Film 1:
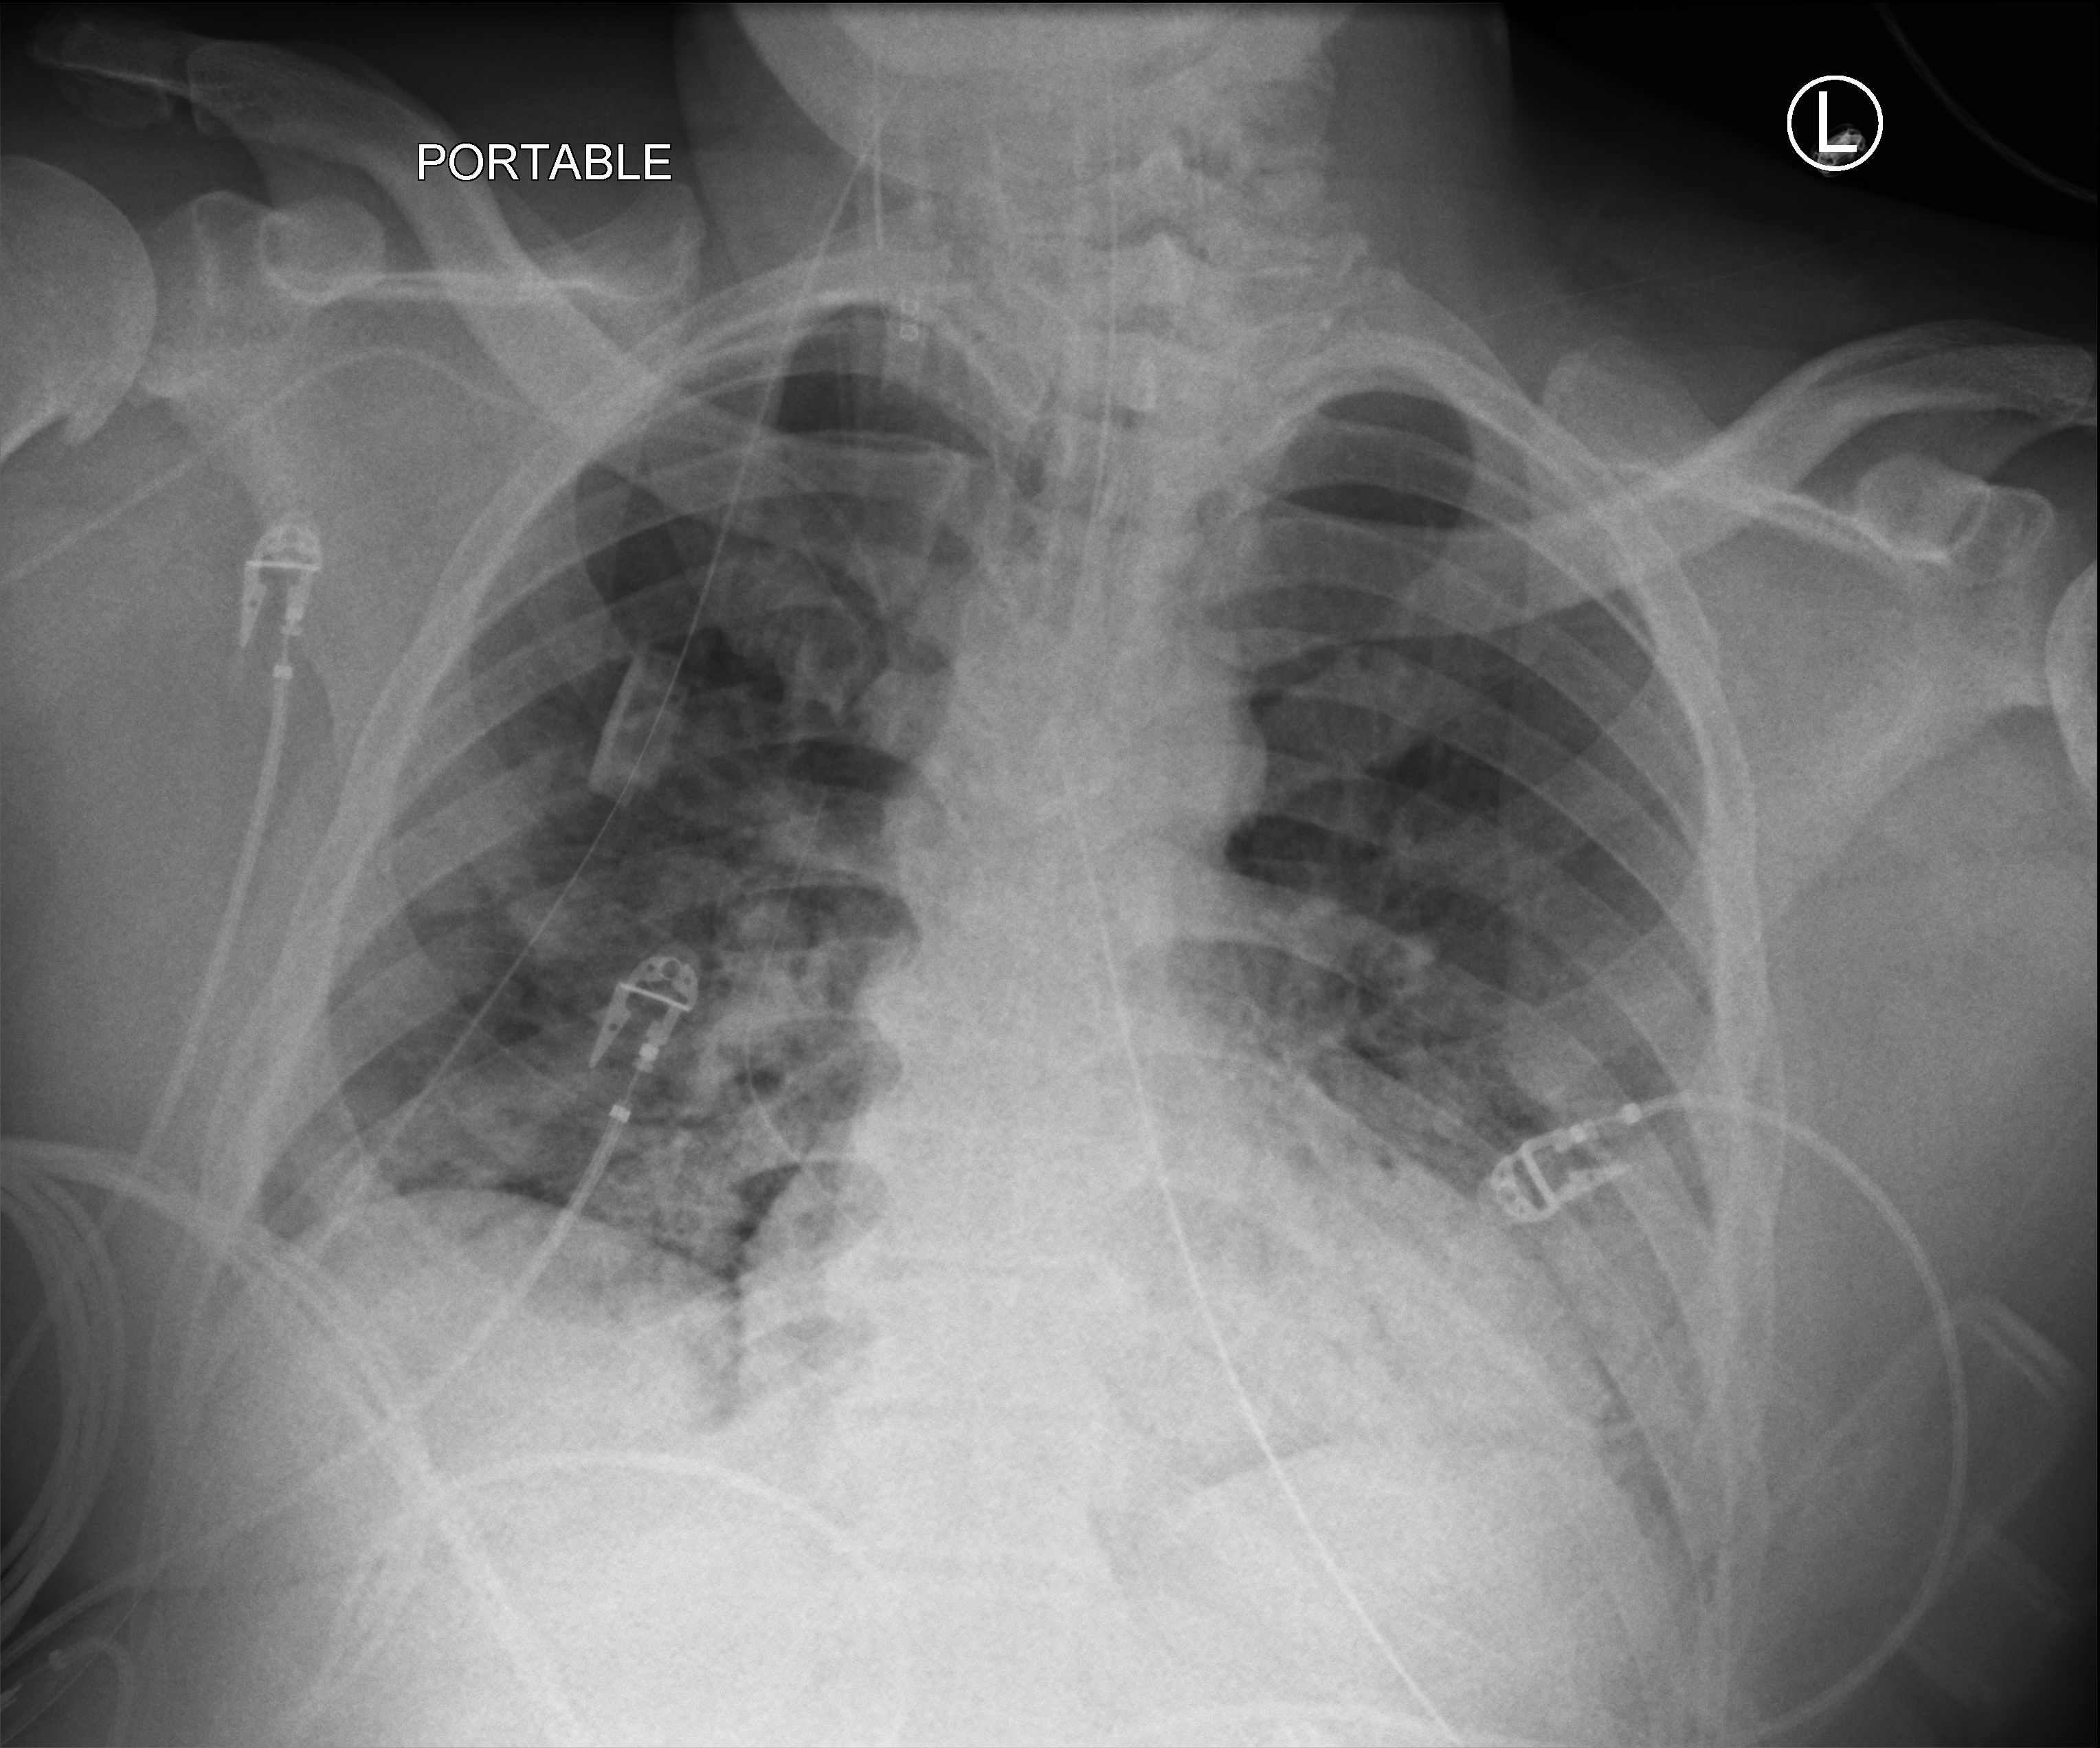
Frontal chest film.
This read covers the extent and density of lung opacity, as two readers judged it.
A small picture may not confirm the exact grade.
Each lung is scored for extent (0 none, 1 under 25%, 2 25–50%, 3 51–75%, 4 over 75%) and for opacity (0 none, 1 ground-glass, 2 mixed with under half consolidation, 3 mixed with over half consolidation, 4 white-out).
Reader 1: extent right 2, left 2 (total 4); opacity right 2, left 3 (total 5).
Reader 2: extent right 2, left 2 (total 4); opacity right 2, left 2 (total 4).
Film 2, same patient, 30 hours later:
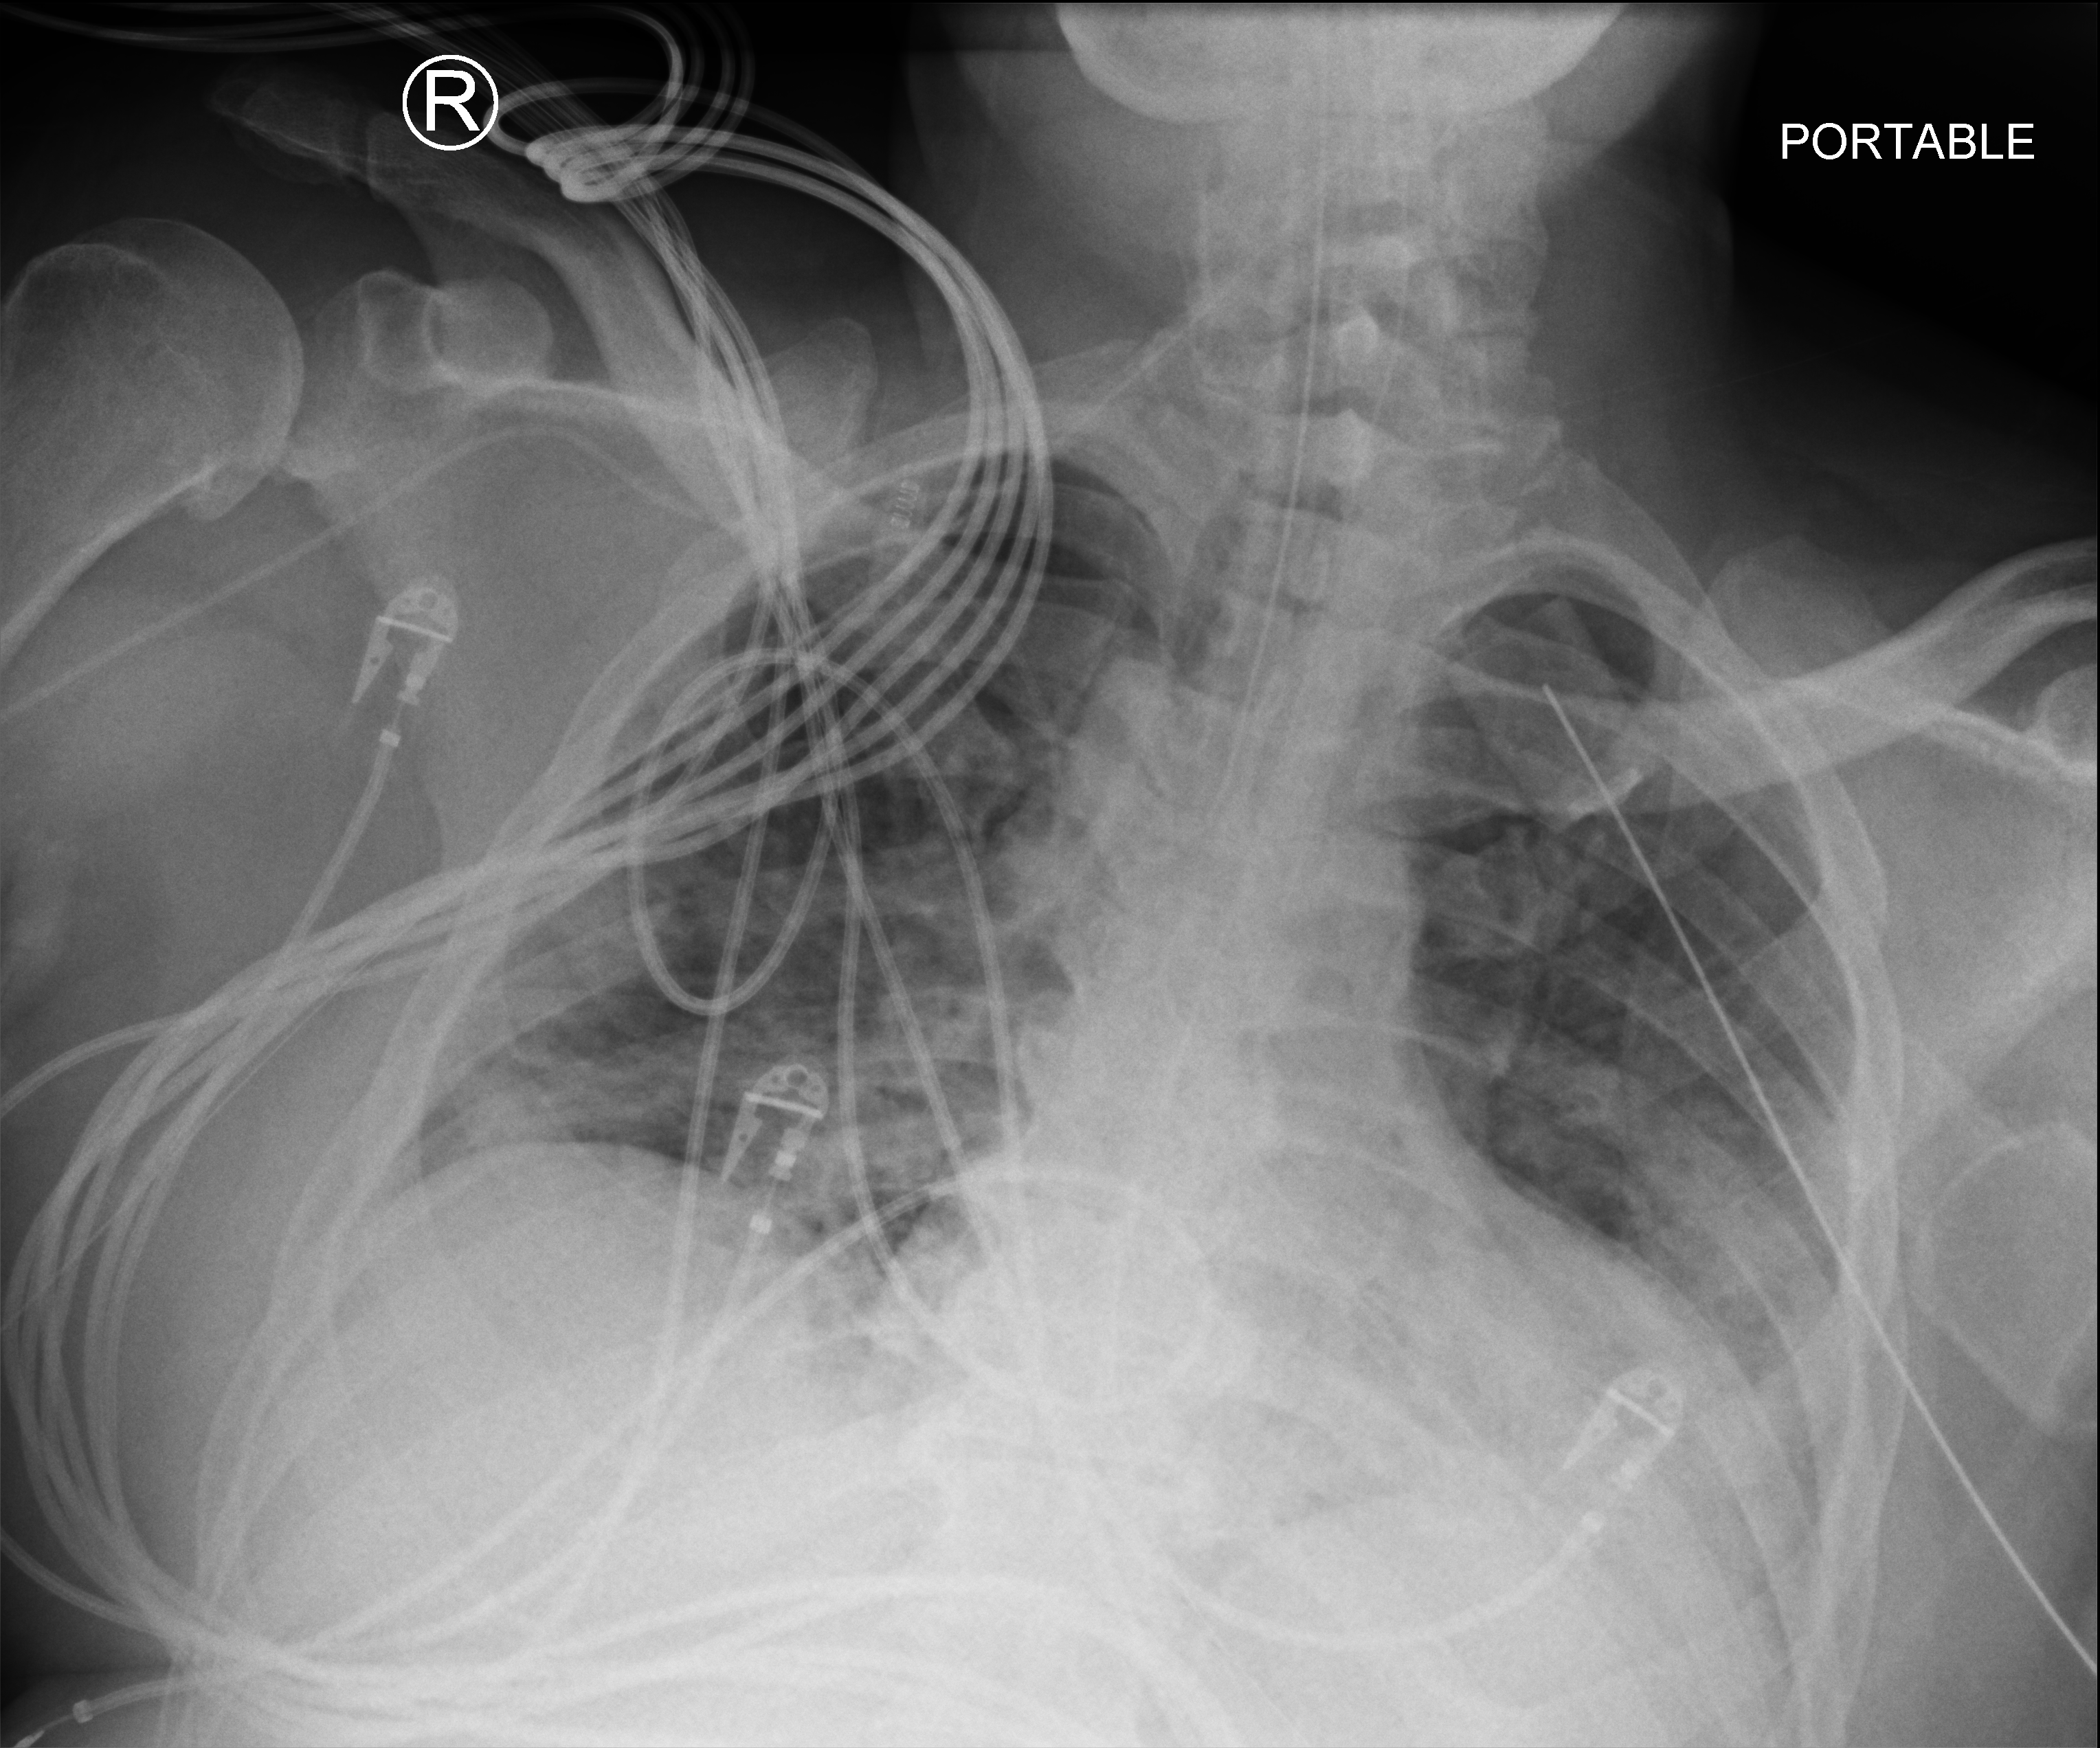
Reader 1: extent right 2, left 2 (total 4); opacity right 2, left 3 (total 5).
Reader 2: extent right 2, left 2 (total 4); opacity right 2, left 2 (total 4).
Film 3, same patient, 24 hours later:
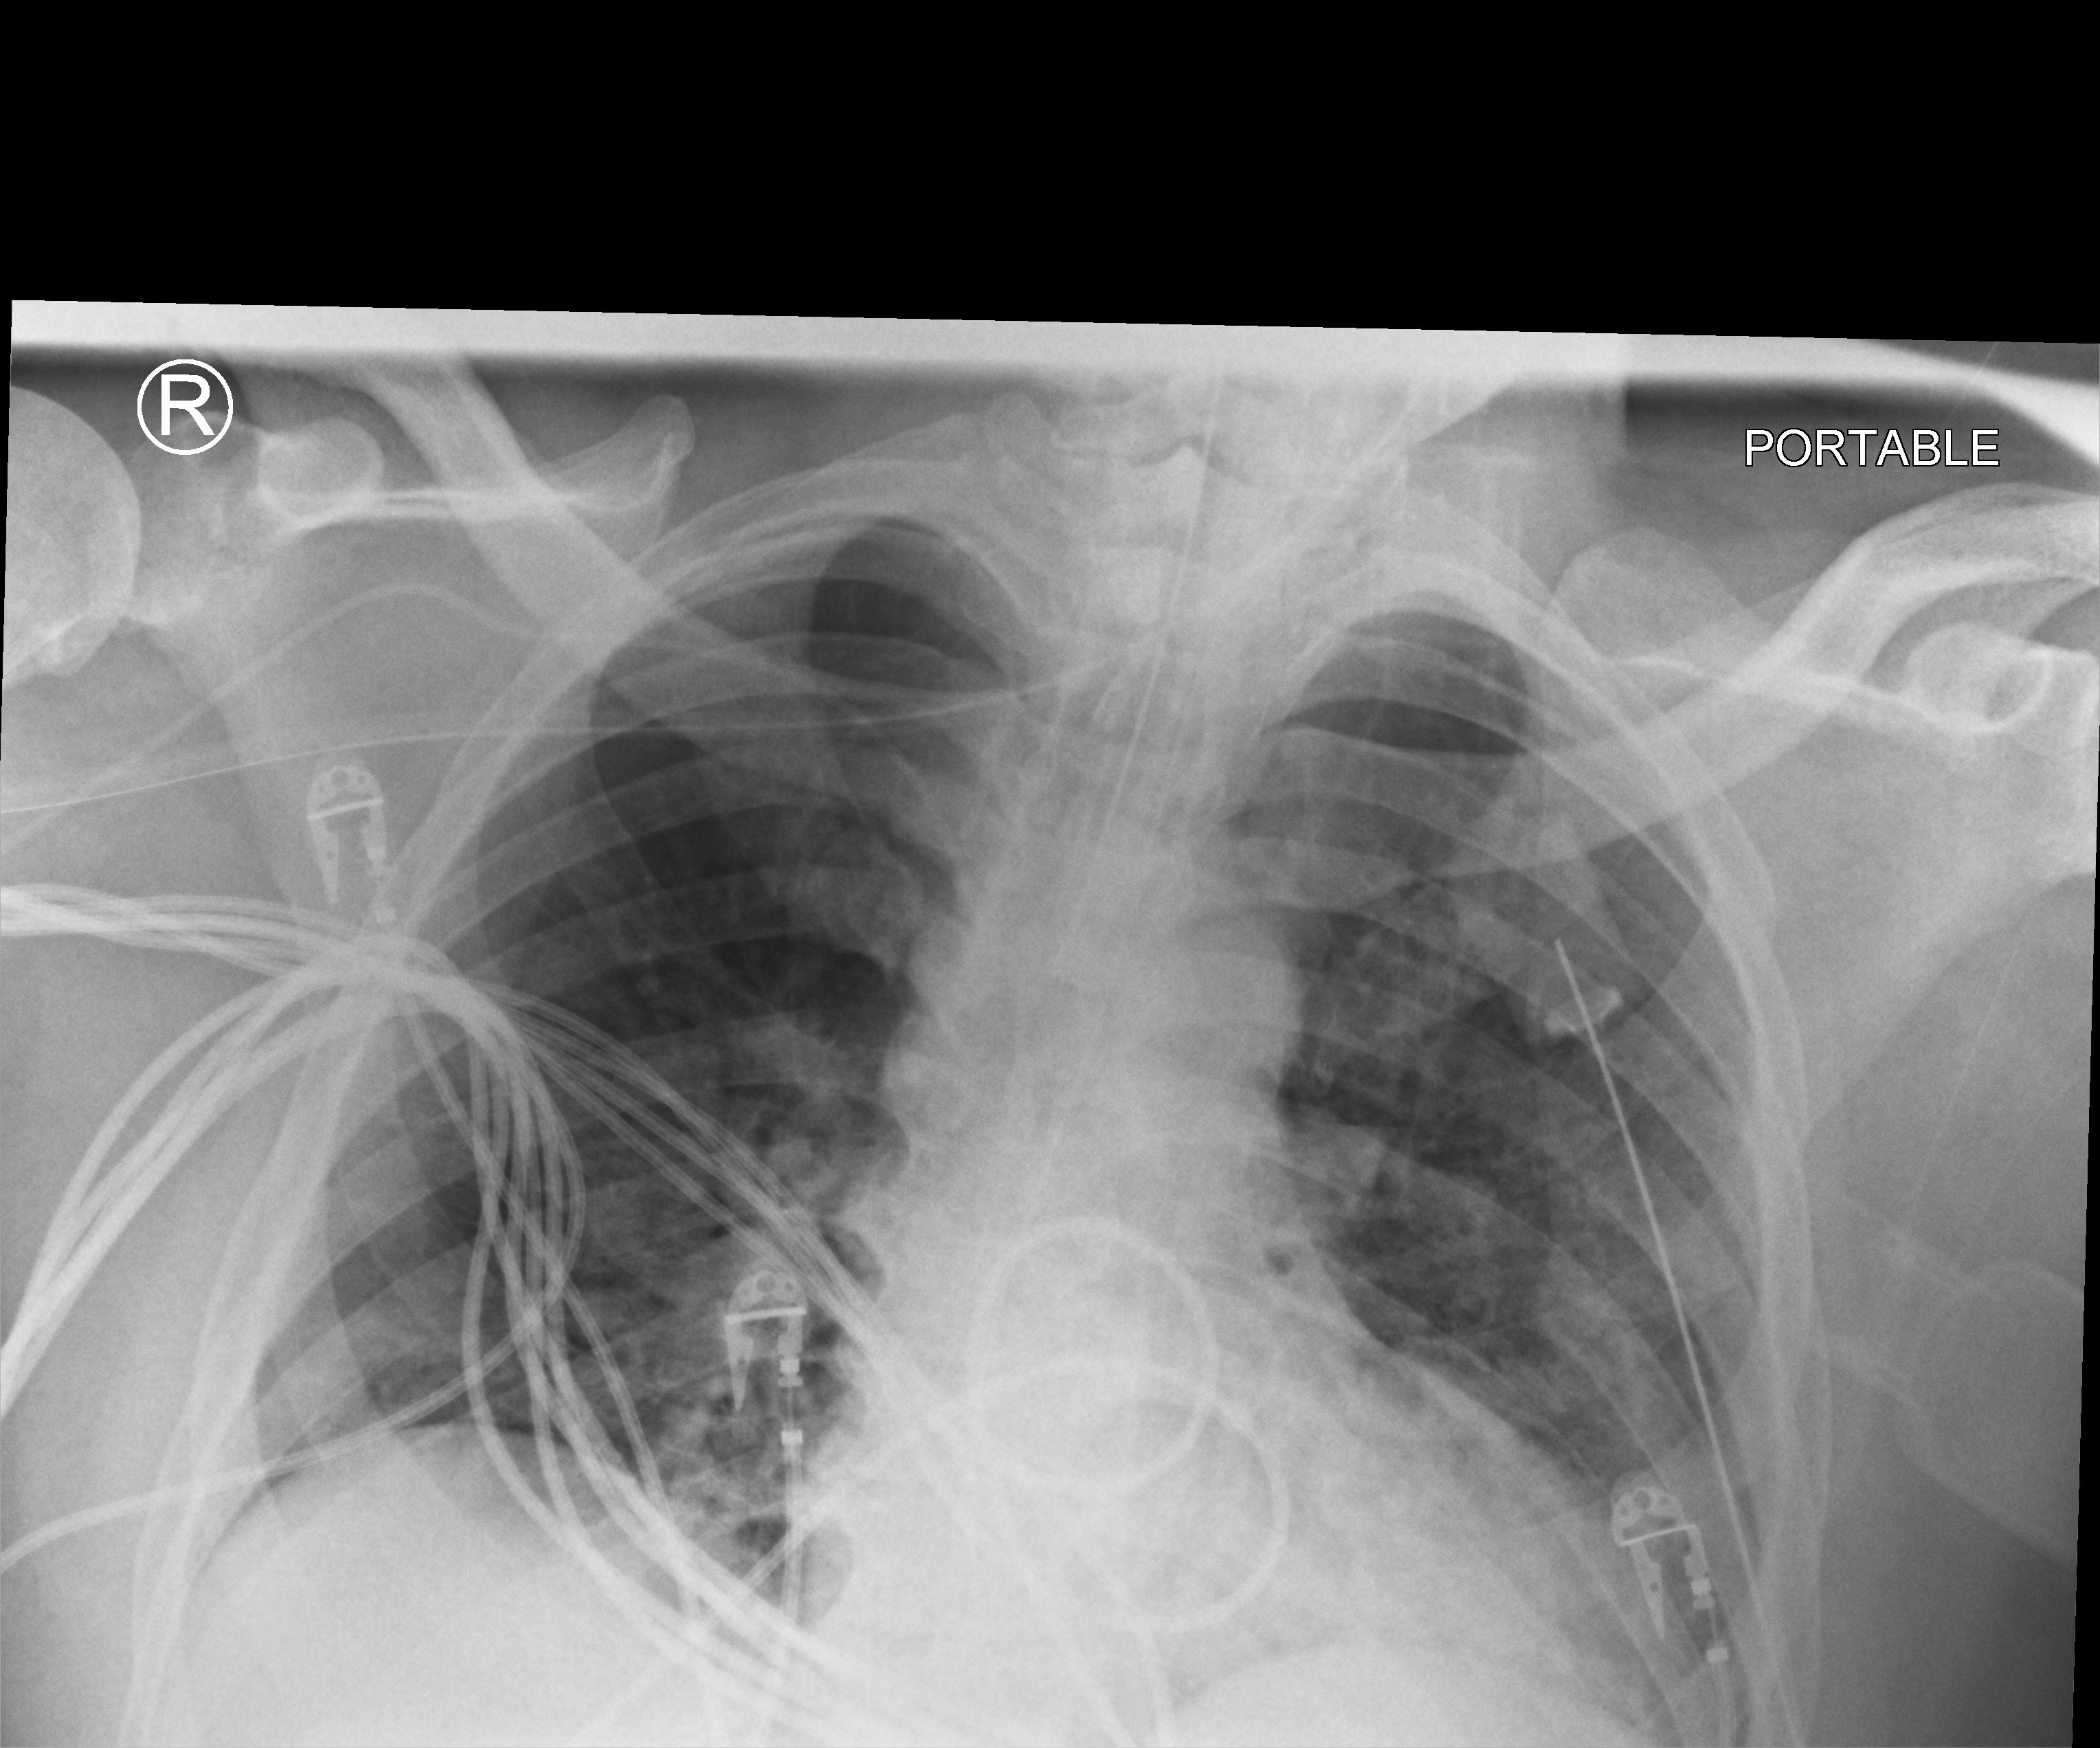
Reader 1: extent right 2, left 2 (total 4); opacity right 2, left 3 (total 5).
Reader 2: extent right 1, left 2 (total 3); opacity right 1, left 2 (total 3).
Mean total extent fell from 4 of 8 on the first film to 3.5 on the last.